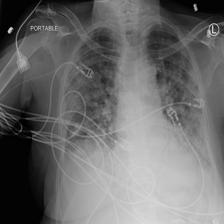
Chest X-ray, frontal view.
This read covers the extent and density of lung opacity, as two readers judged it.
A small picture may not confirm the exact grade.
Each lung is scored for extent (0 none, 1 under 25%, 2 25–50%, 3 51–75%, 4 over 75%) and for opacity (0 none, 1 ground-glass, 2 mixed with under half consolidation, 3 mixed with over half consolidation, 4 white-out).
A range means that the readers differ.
Right lung extent 4, opacity 3; left lung extent 4, opacity 3. Mean totals: extent 8 of 8, opacity 6 of 8.